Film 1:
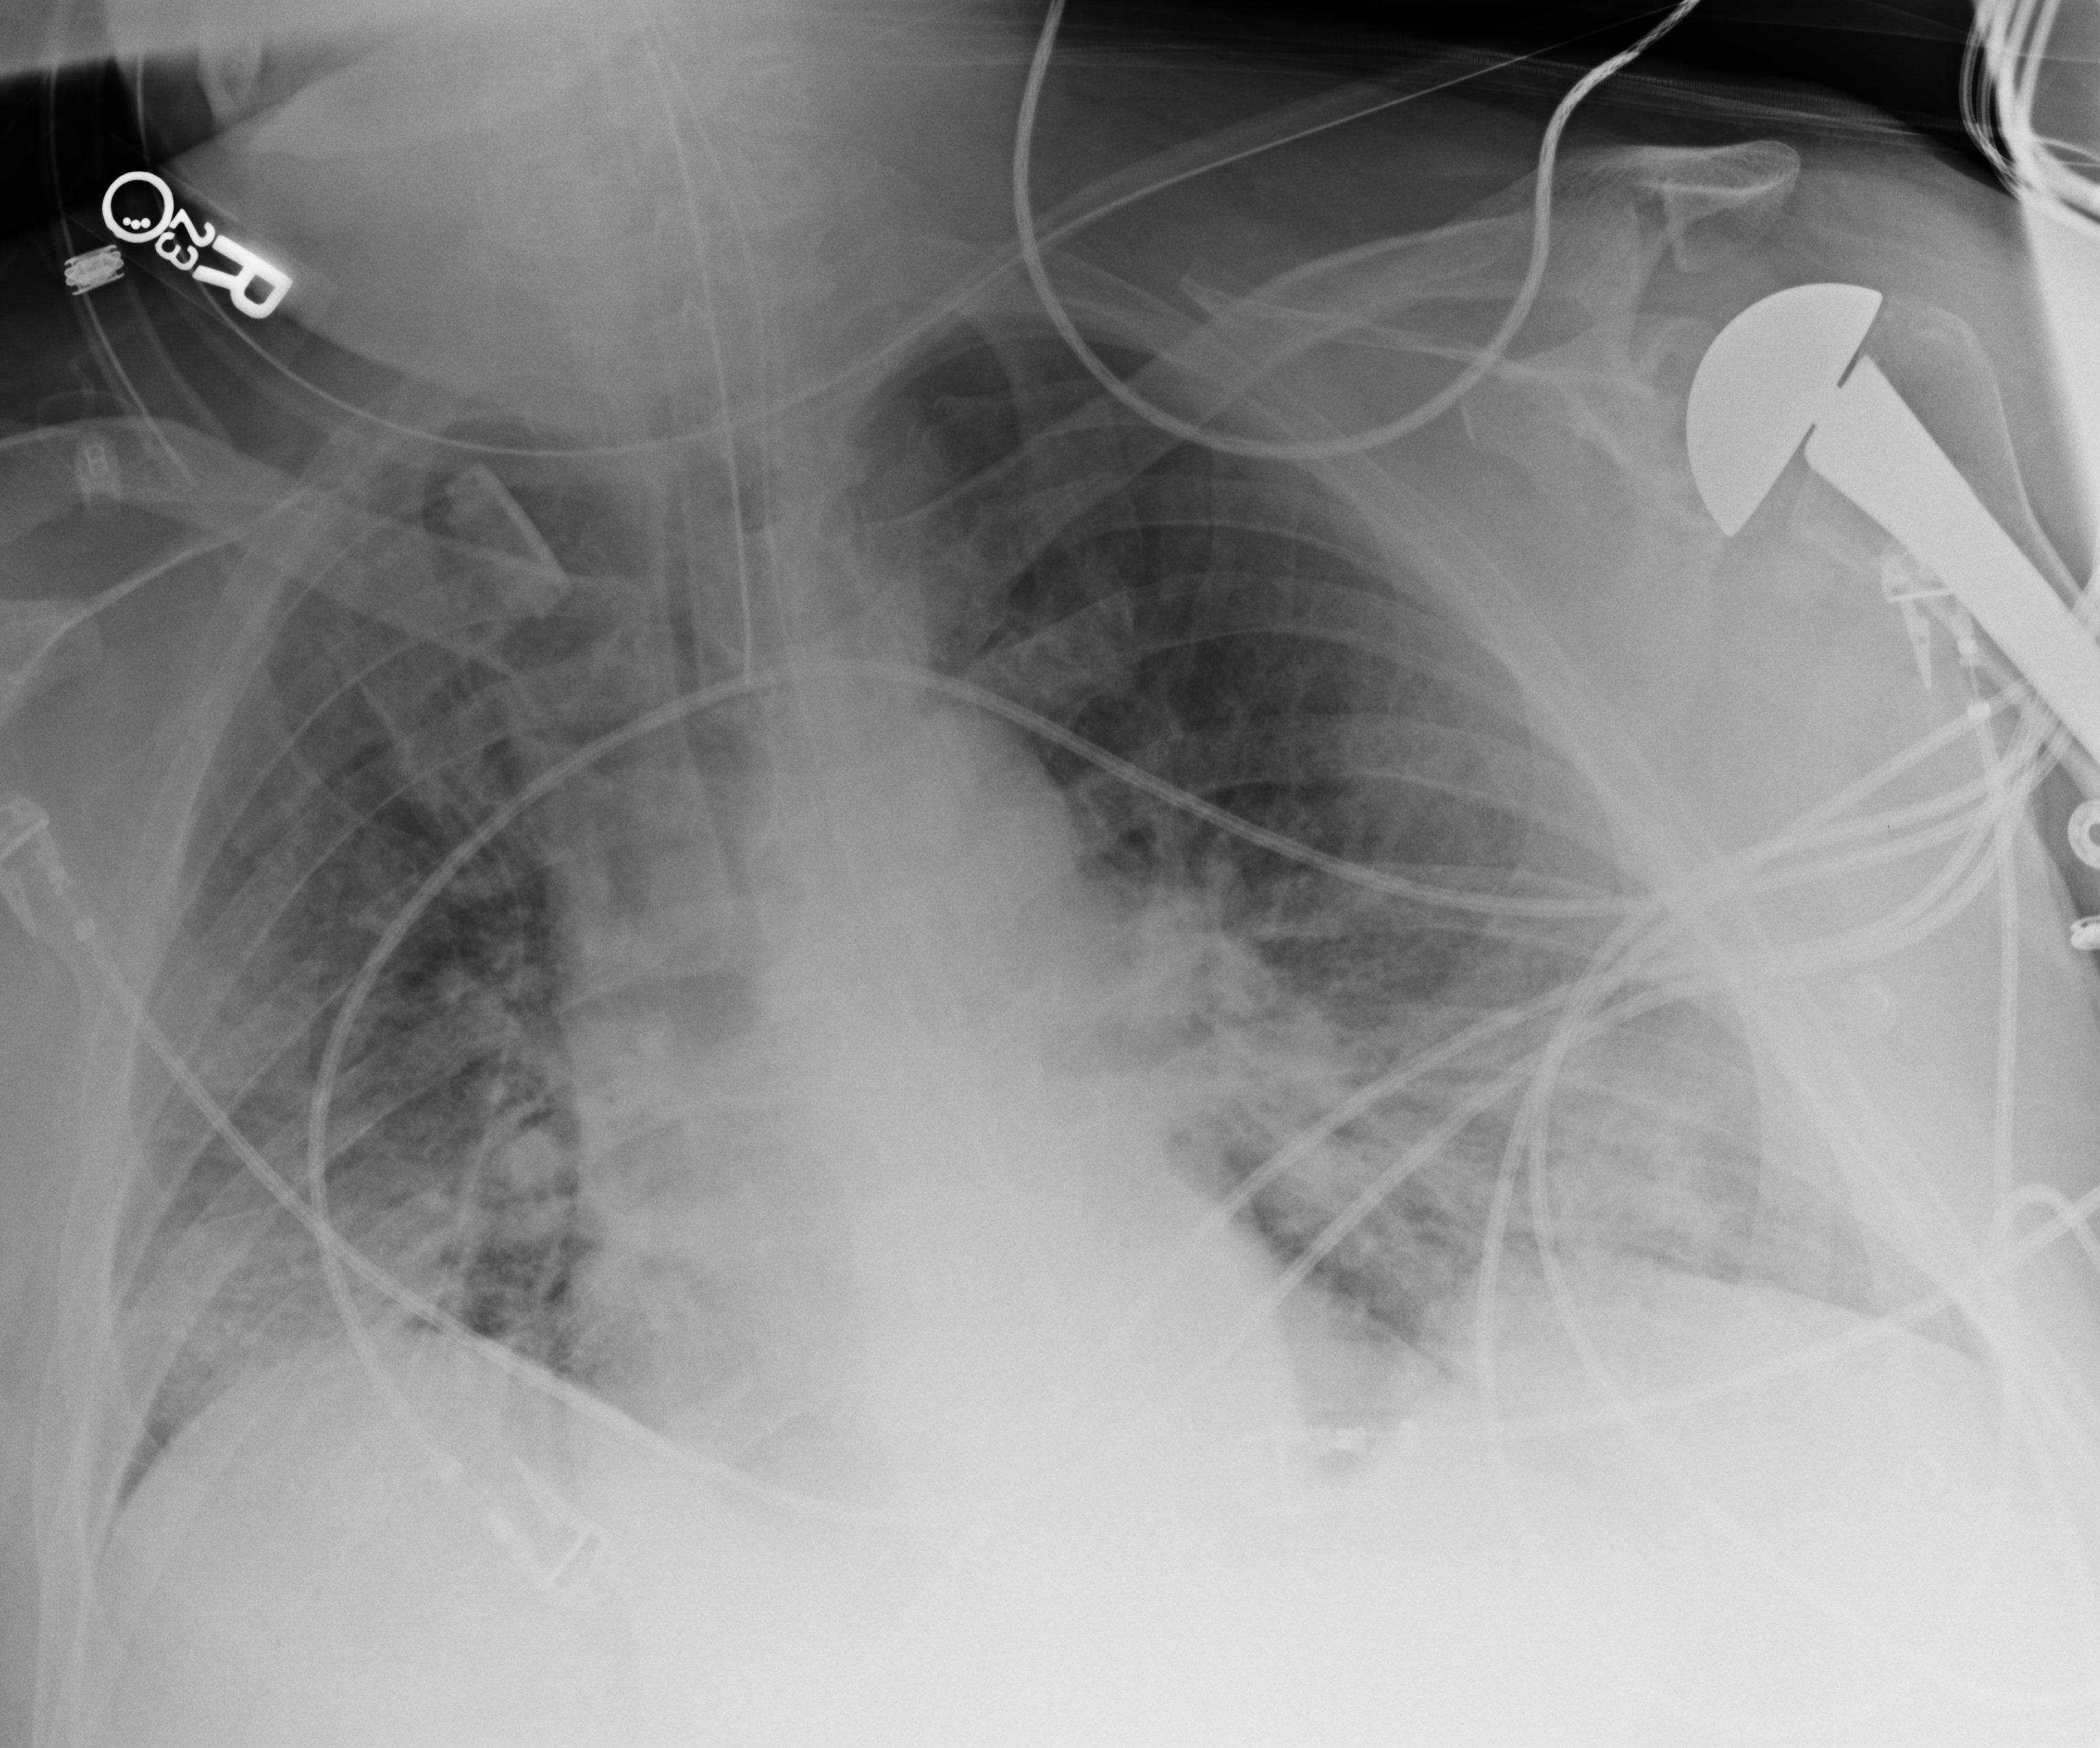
Frontal chest film.
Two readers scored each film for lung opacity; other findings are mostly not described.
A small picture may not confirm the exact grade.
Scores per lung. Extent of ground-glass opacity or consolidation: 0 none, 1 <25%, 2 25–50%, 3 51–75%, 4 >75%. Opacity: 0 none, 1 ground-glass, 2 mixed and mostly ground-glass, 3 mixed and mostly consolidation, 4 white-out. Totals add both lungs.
Reader 1: extent right 3, left 1 (total 4); opacity right 1, left 1 (total 2).
Reader 2: extent right 3, left 3 (total 6); opacity right 1, left 2 (total 3).
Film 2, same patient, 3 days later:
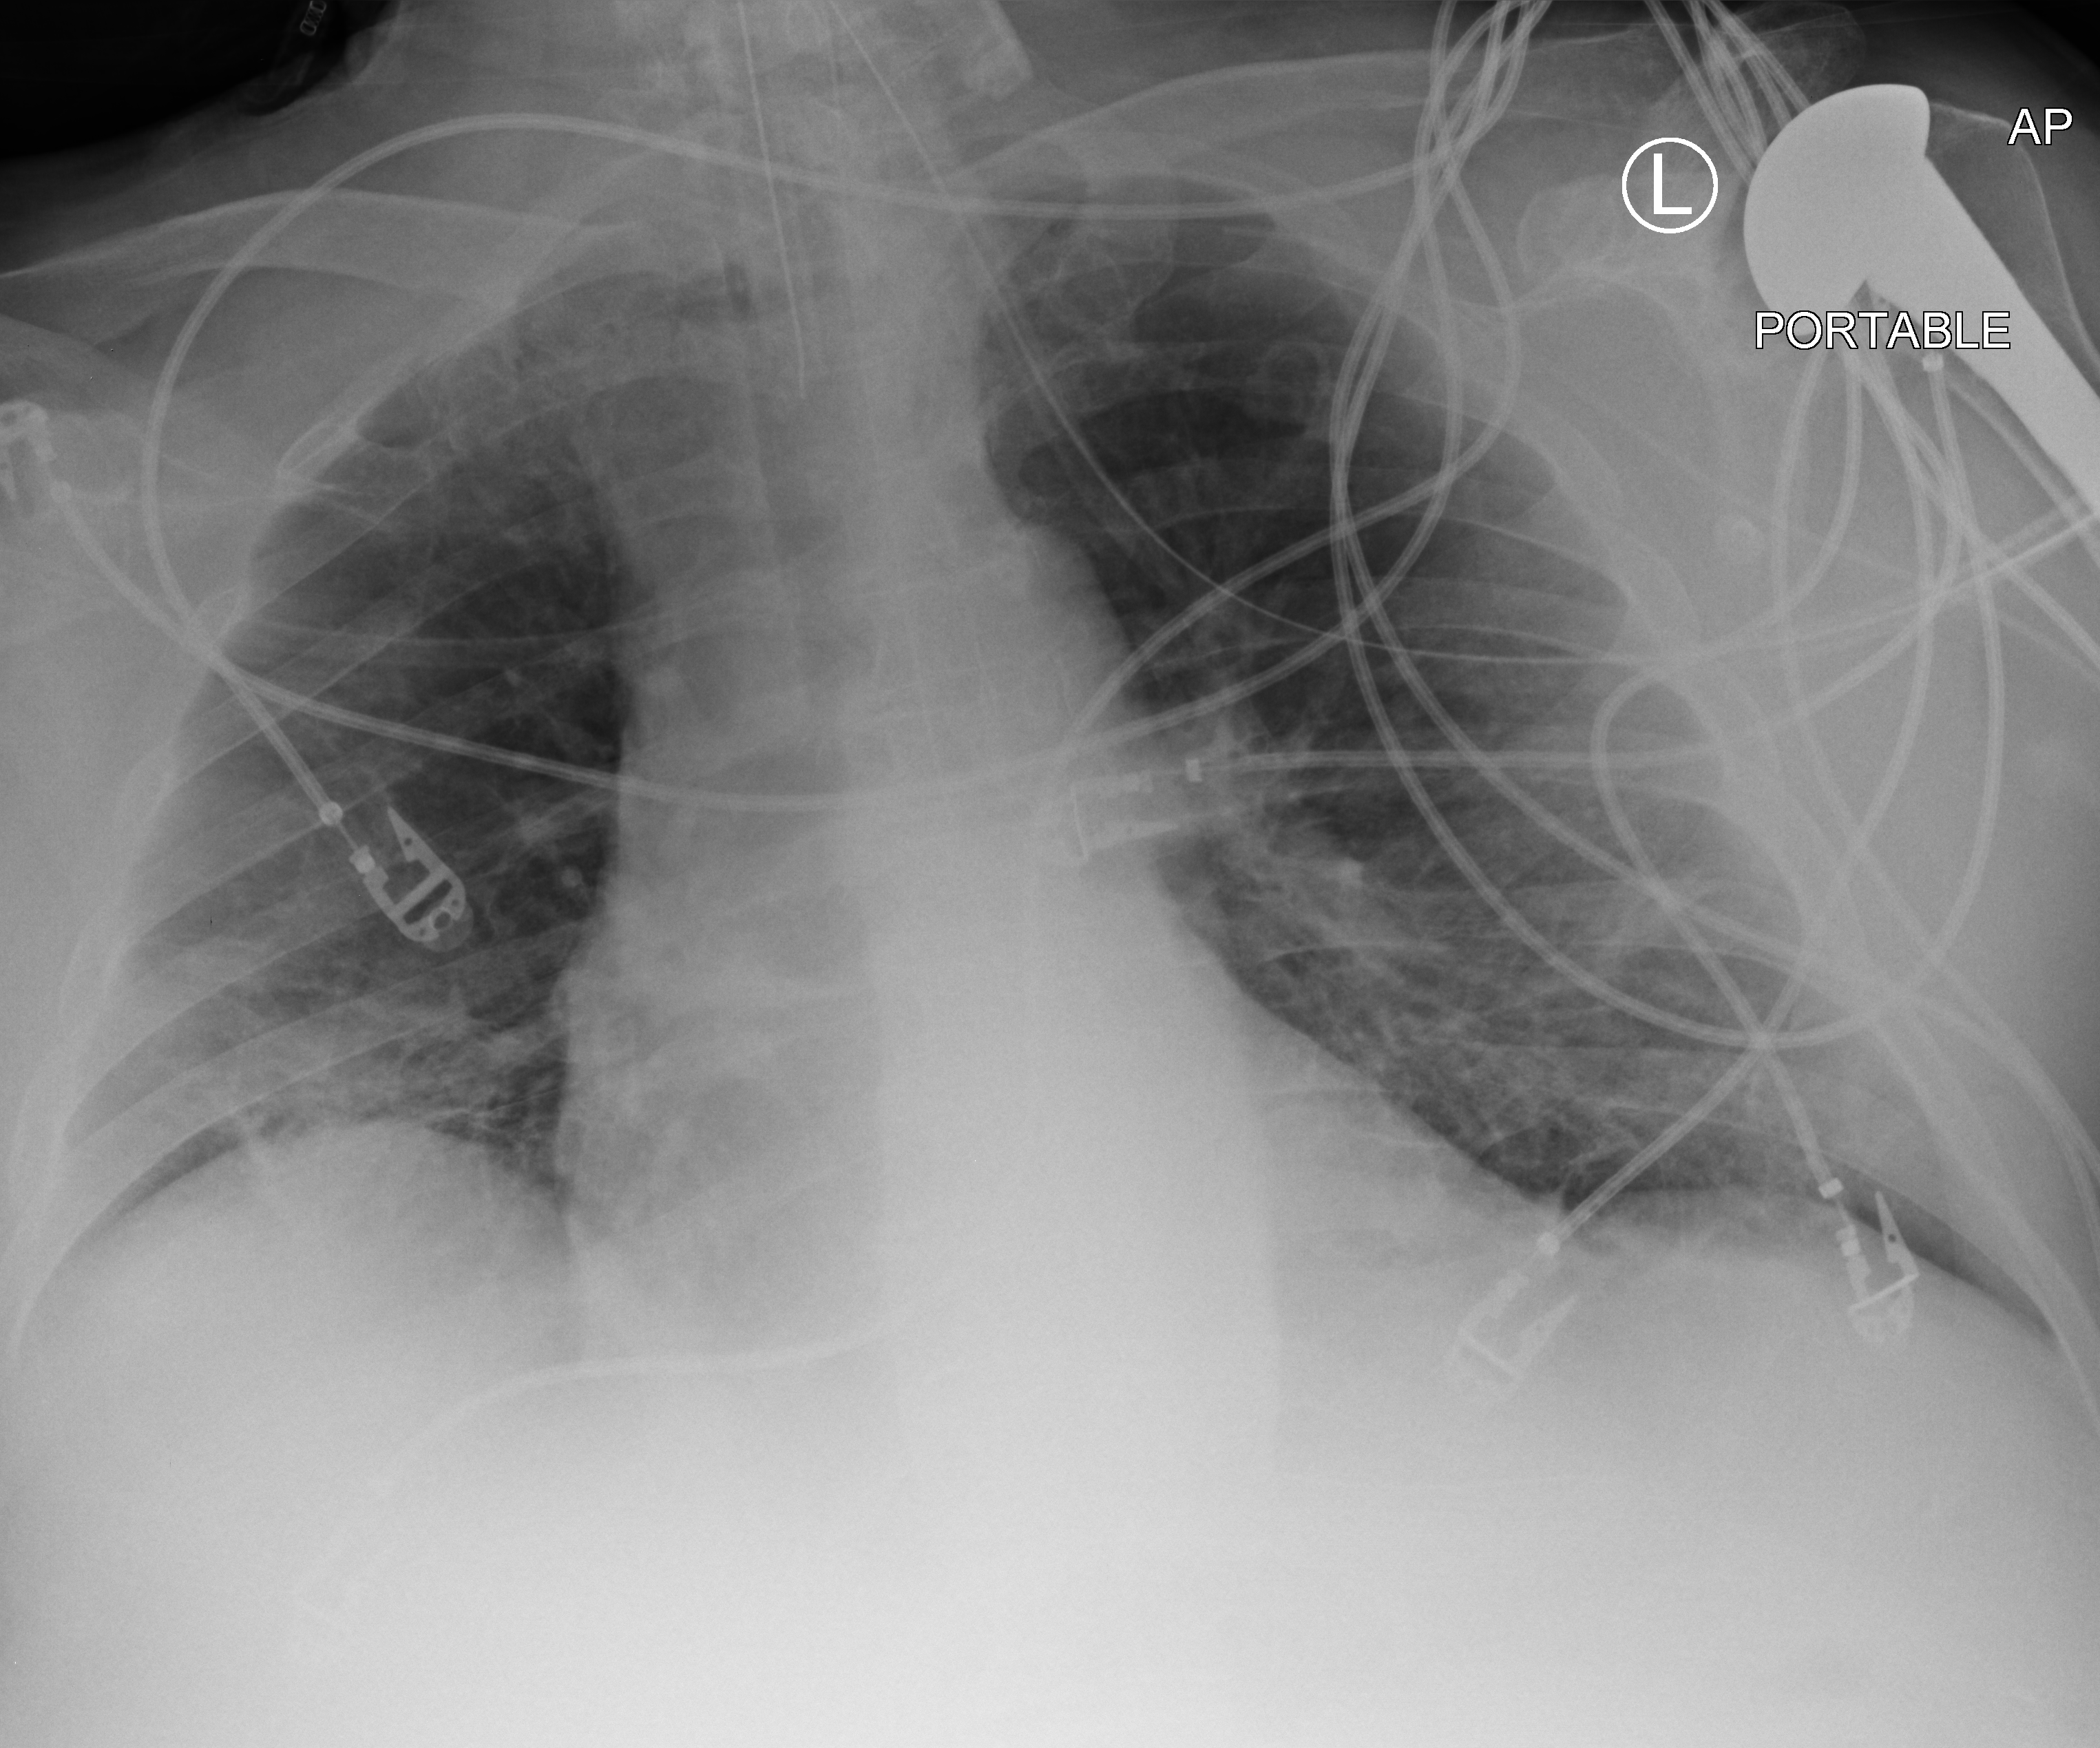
Reader 1: extent right 1, left 1 (total 2); opacity right 1, left 1 (total 2).
Reader 2: extent right 2, left 1 (total 3); opacity right 2, left 2 (total 4).
Mean total extent fell from 5 of 8 on the first film to 2.5 on the last.